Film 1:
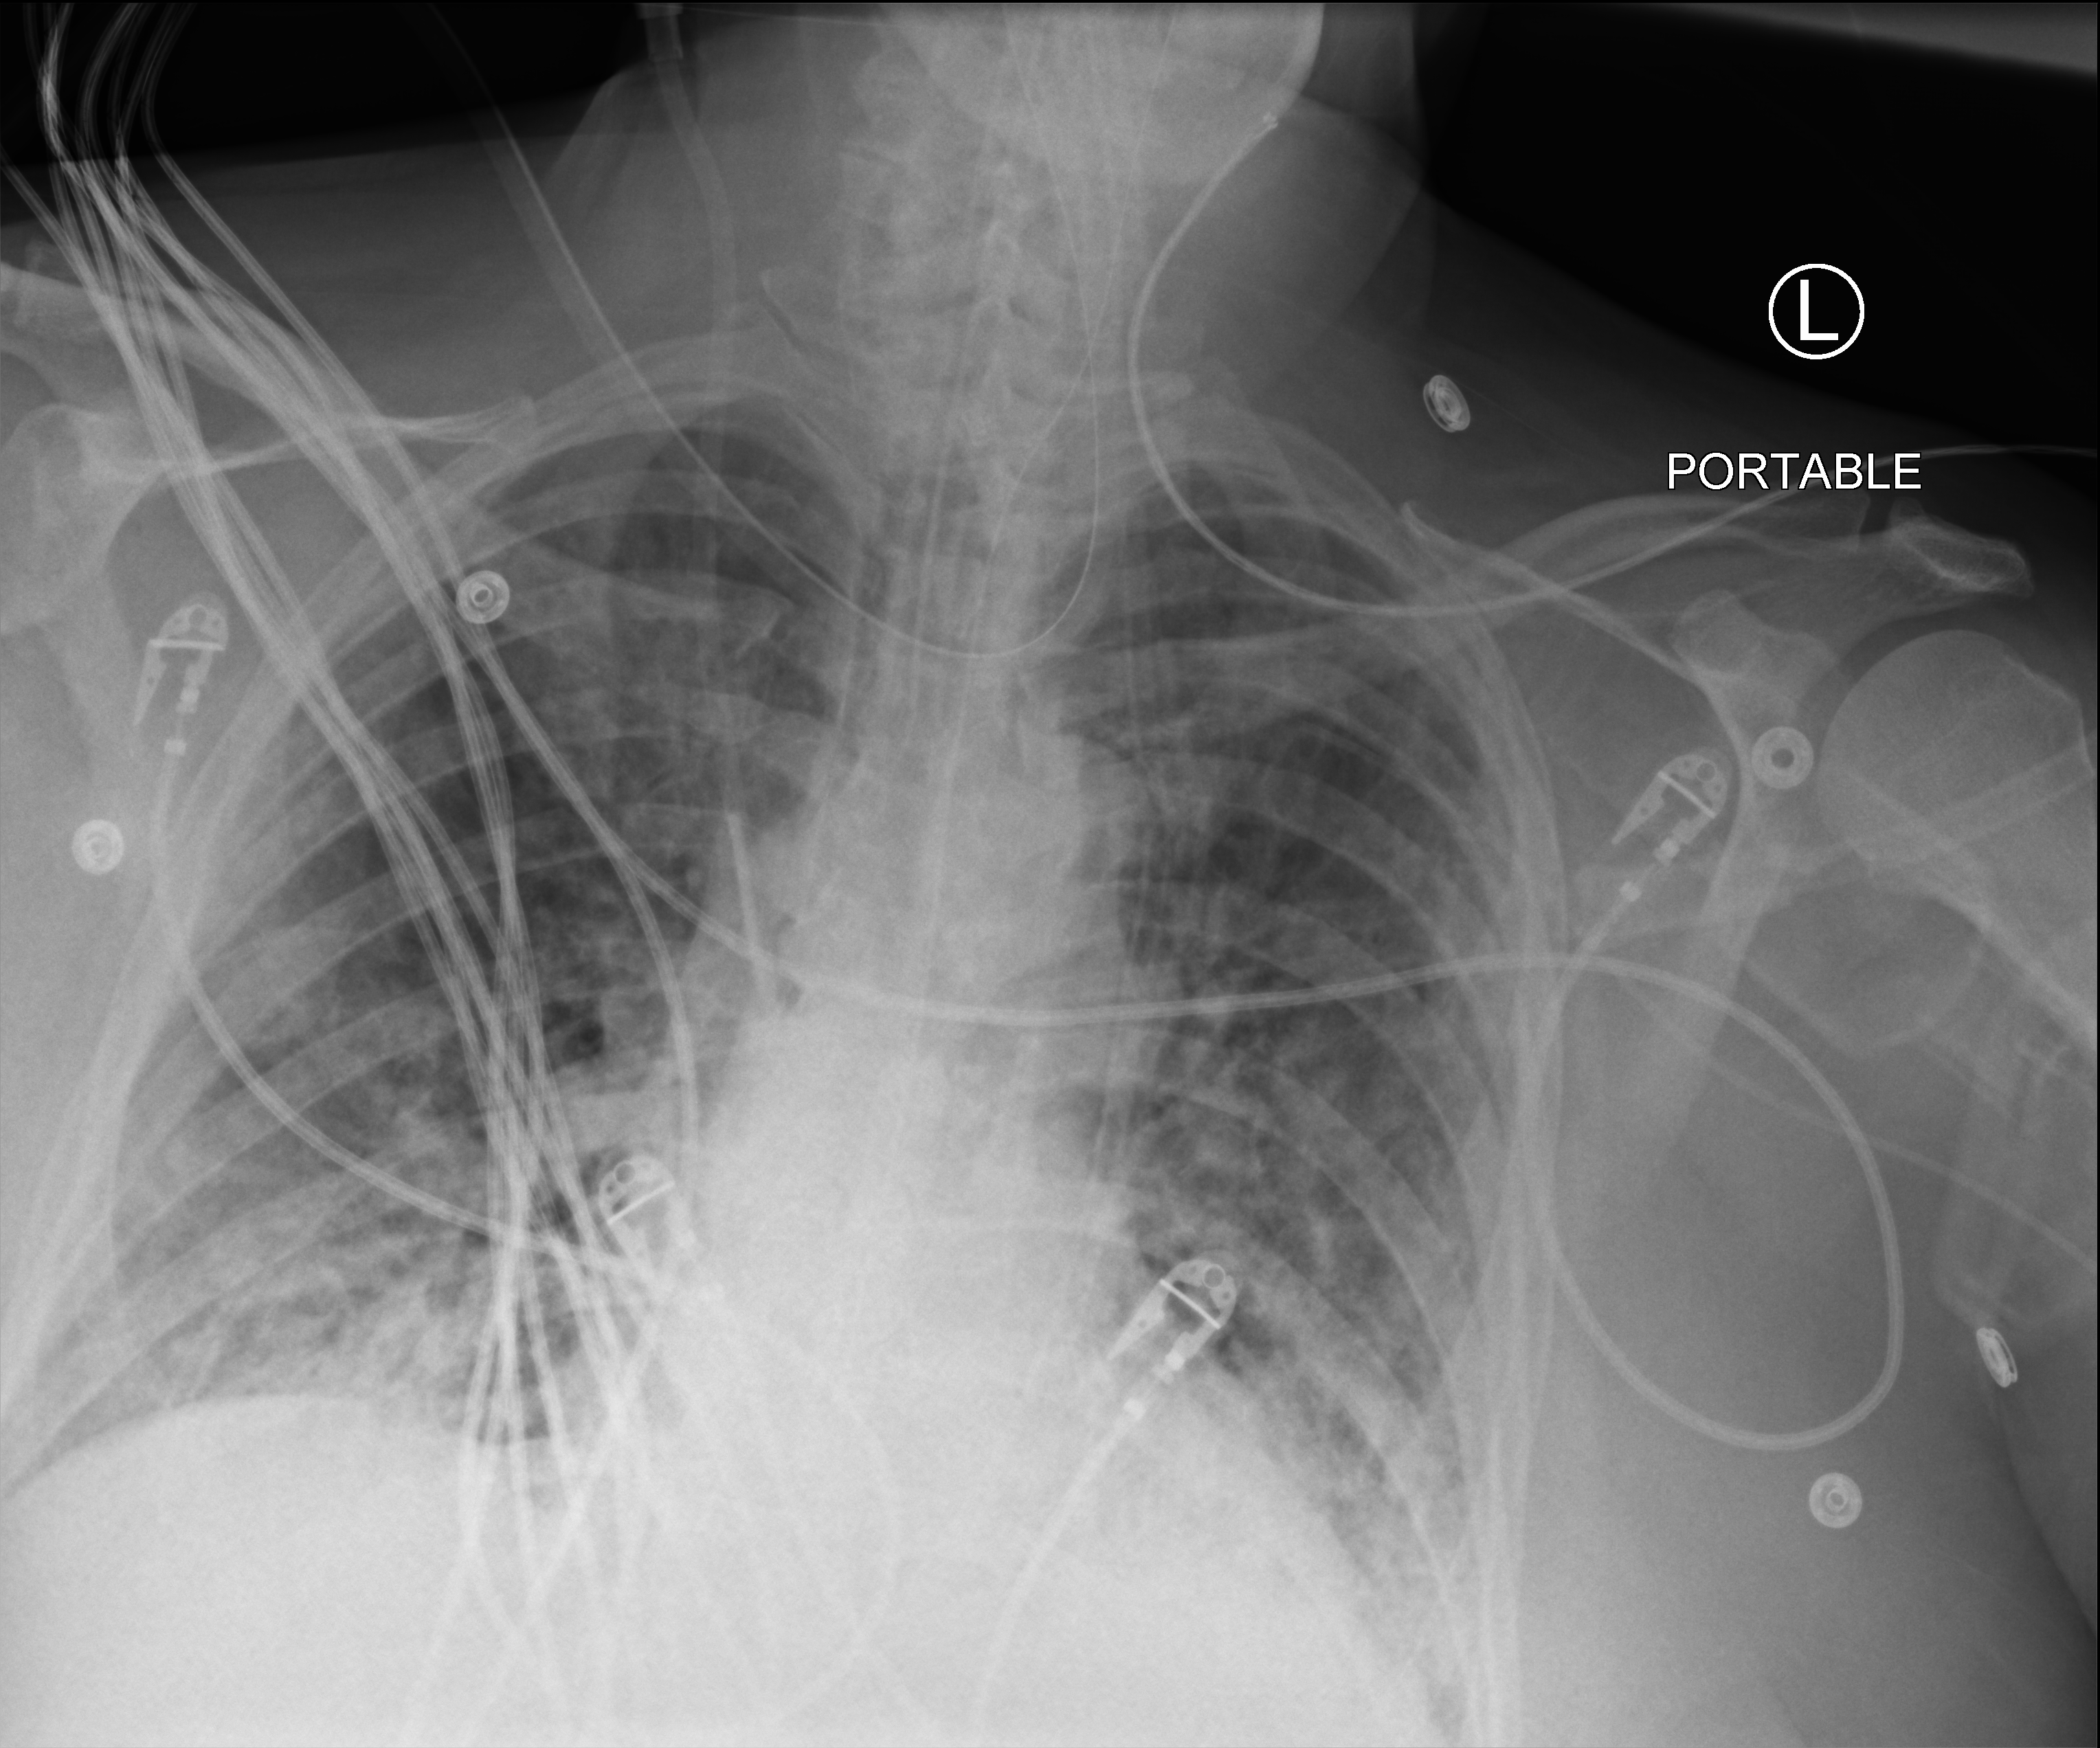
Frontal chest radiograph.
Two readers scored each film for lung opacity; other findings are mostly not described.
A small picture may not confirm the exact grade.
Right lung: one reader saw mixed opacity, mostly ground-glass, involving 51–75%; the other saw mixed opacity, mostly consolidation, involving over 75%. Left lung: one reader saw mixed opacity, mostly ground-glass, involving 51–75%; the other saw mixed opacity, mostly consolidation, involving over 75%.
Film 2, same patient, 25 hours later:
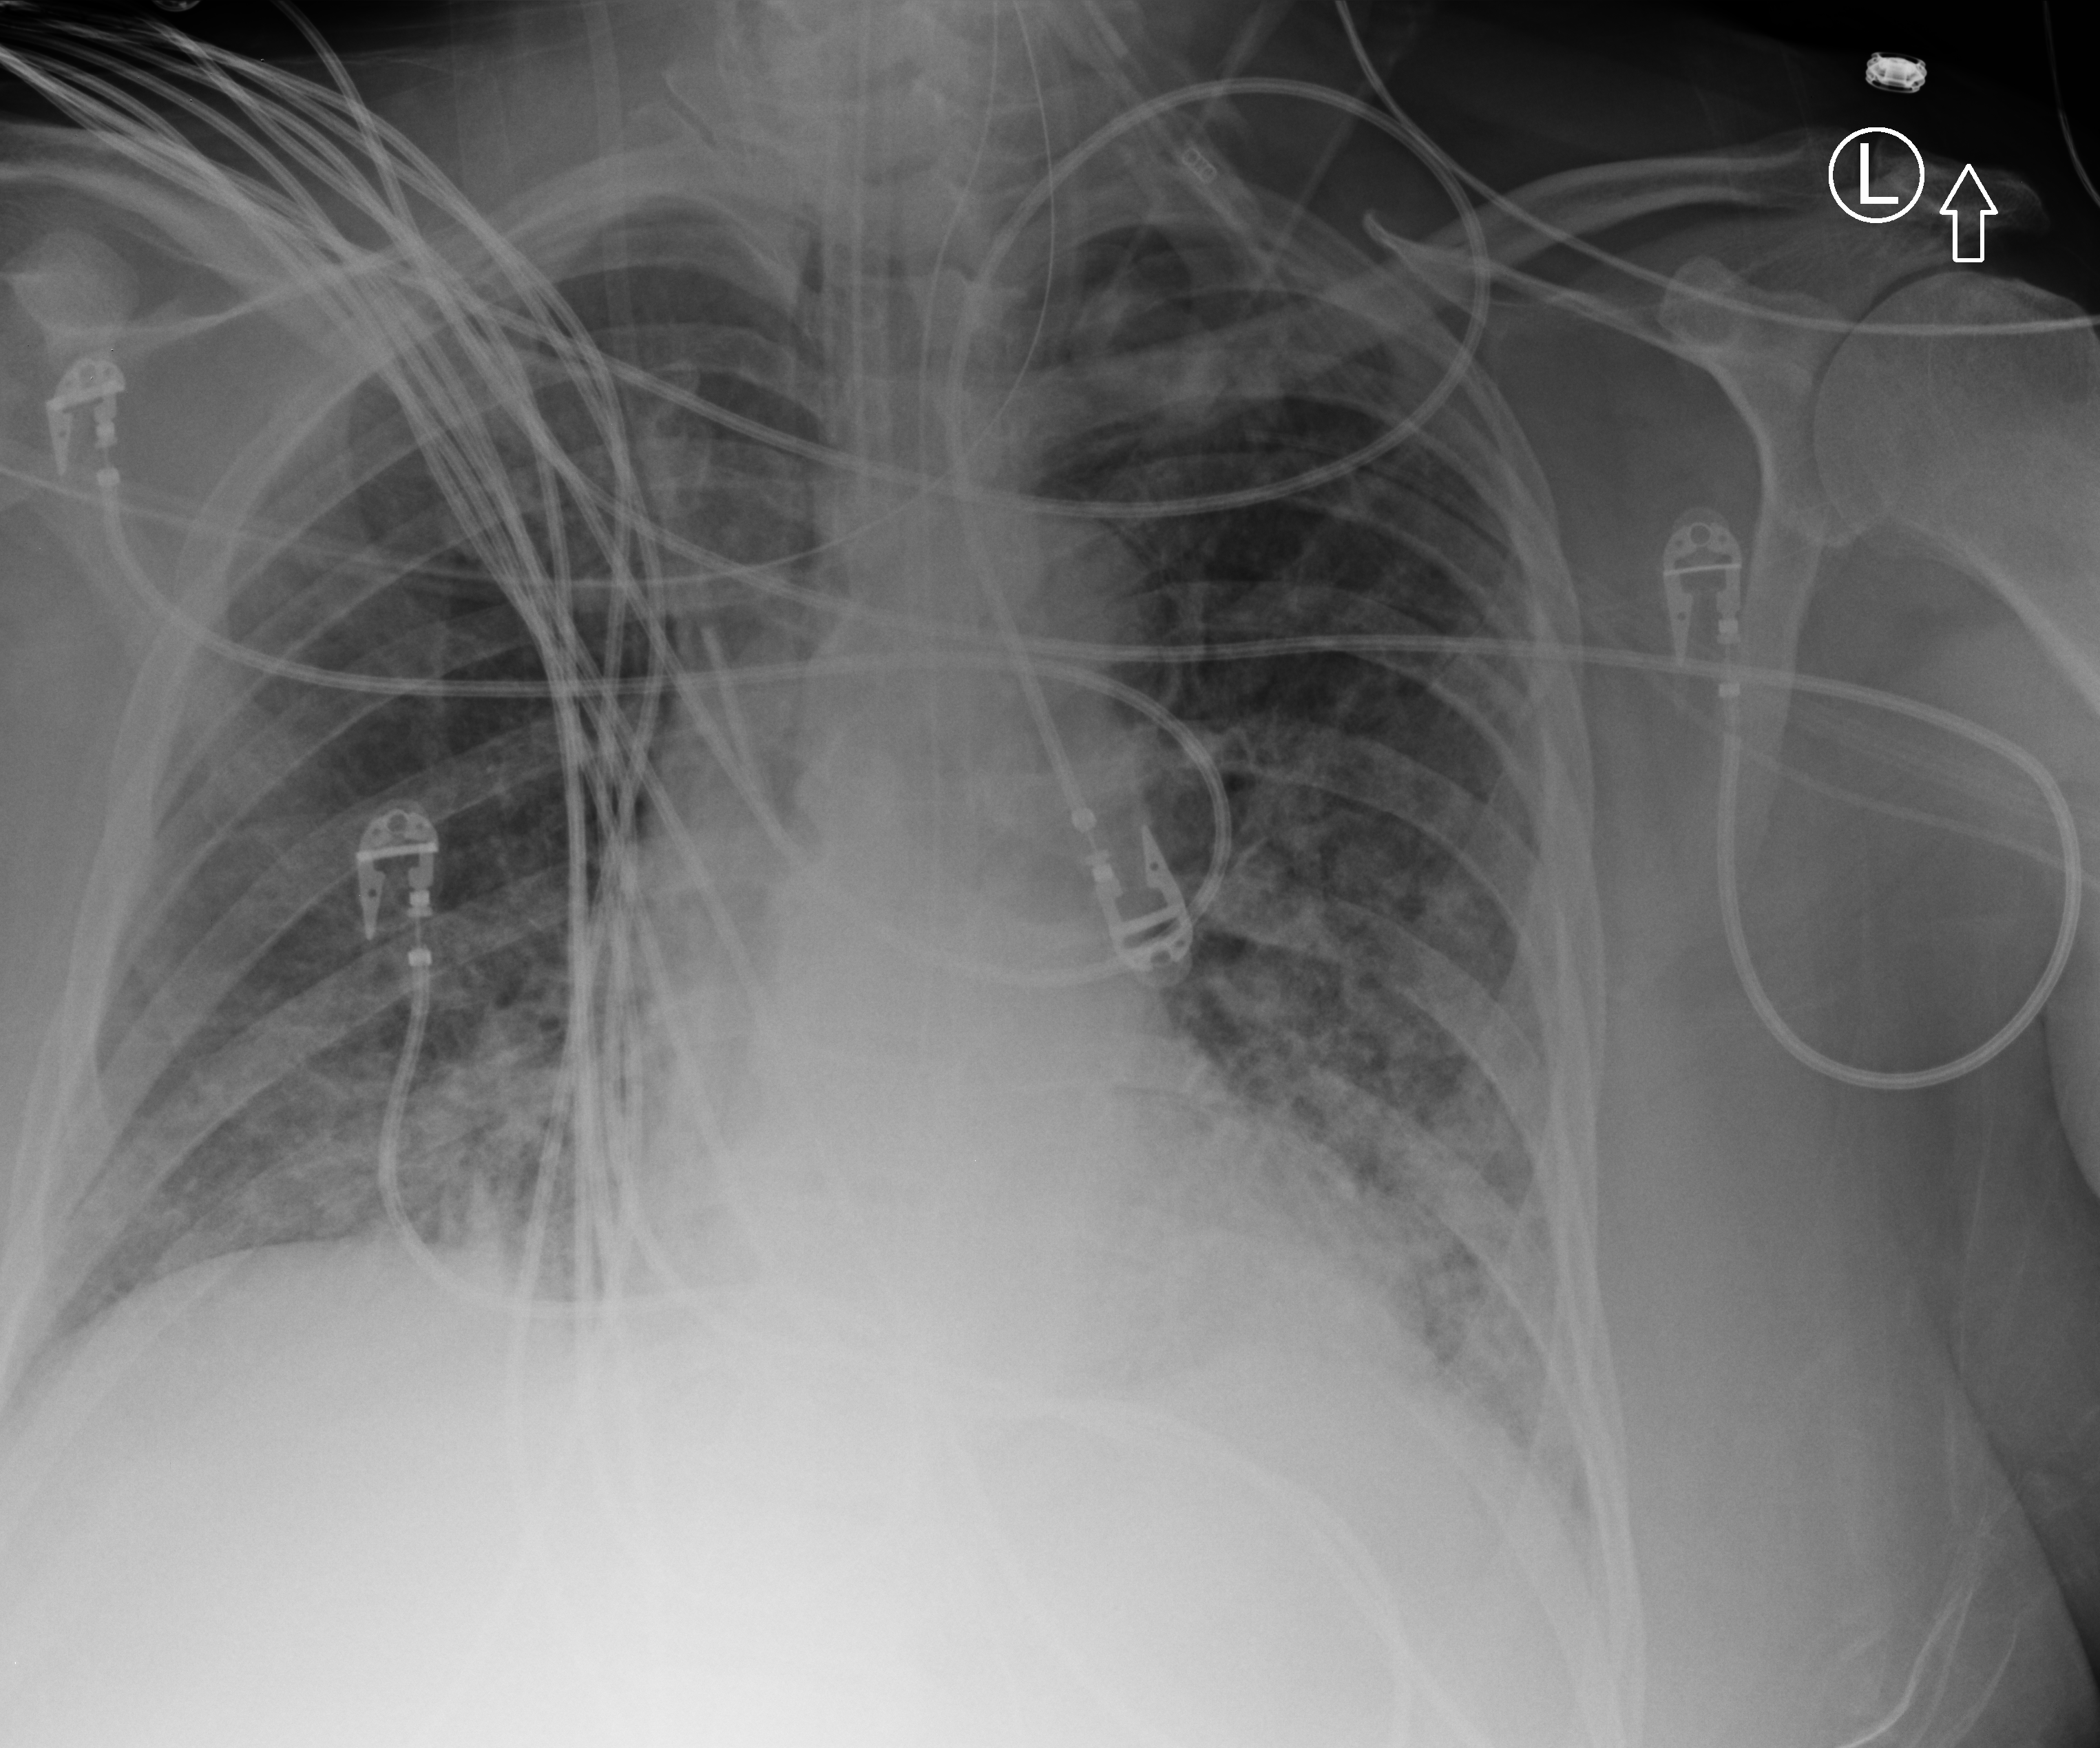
Right lung: one reader saw mixed opacity, mostly ground-glass, involving 25–50%; the other saw mixed opacity, mostly consolidation, involving 51–75%. Left lung: one reader saw mixed opacity, mostly ground-glass, involving 51–75%; the other saw mixed opacity, mostly consolidation, involving 51–75%.
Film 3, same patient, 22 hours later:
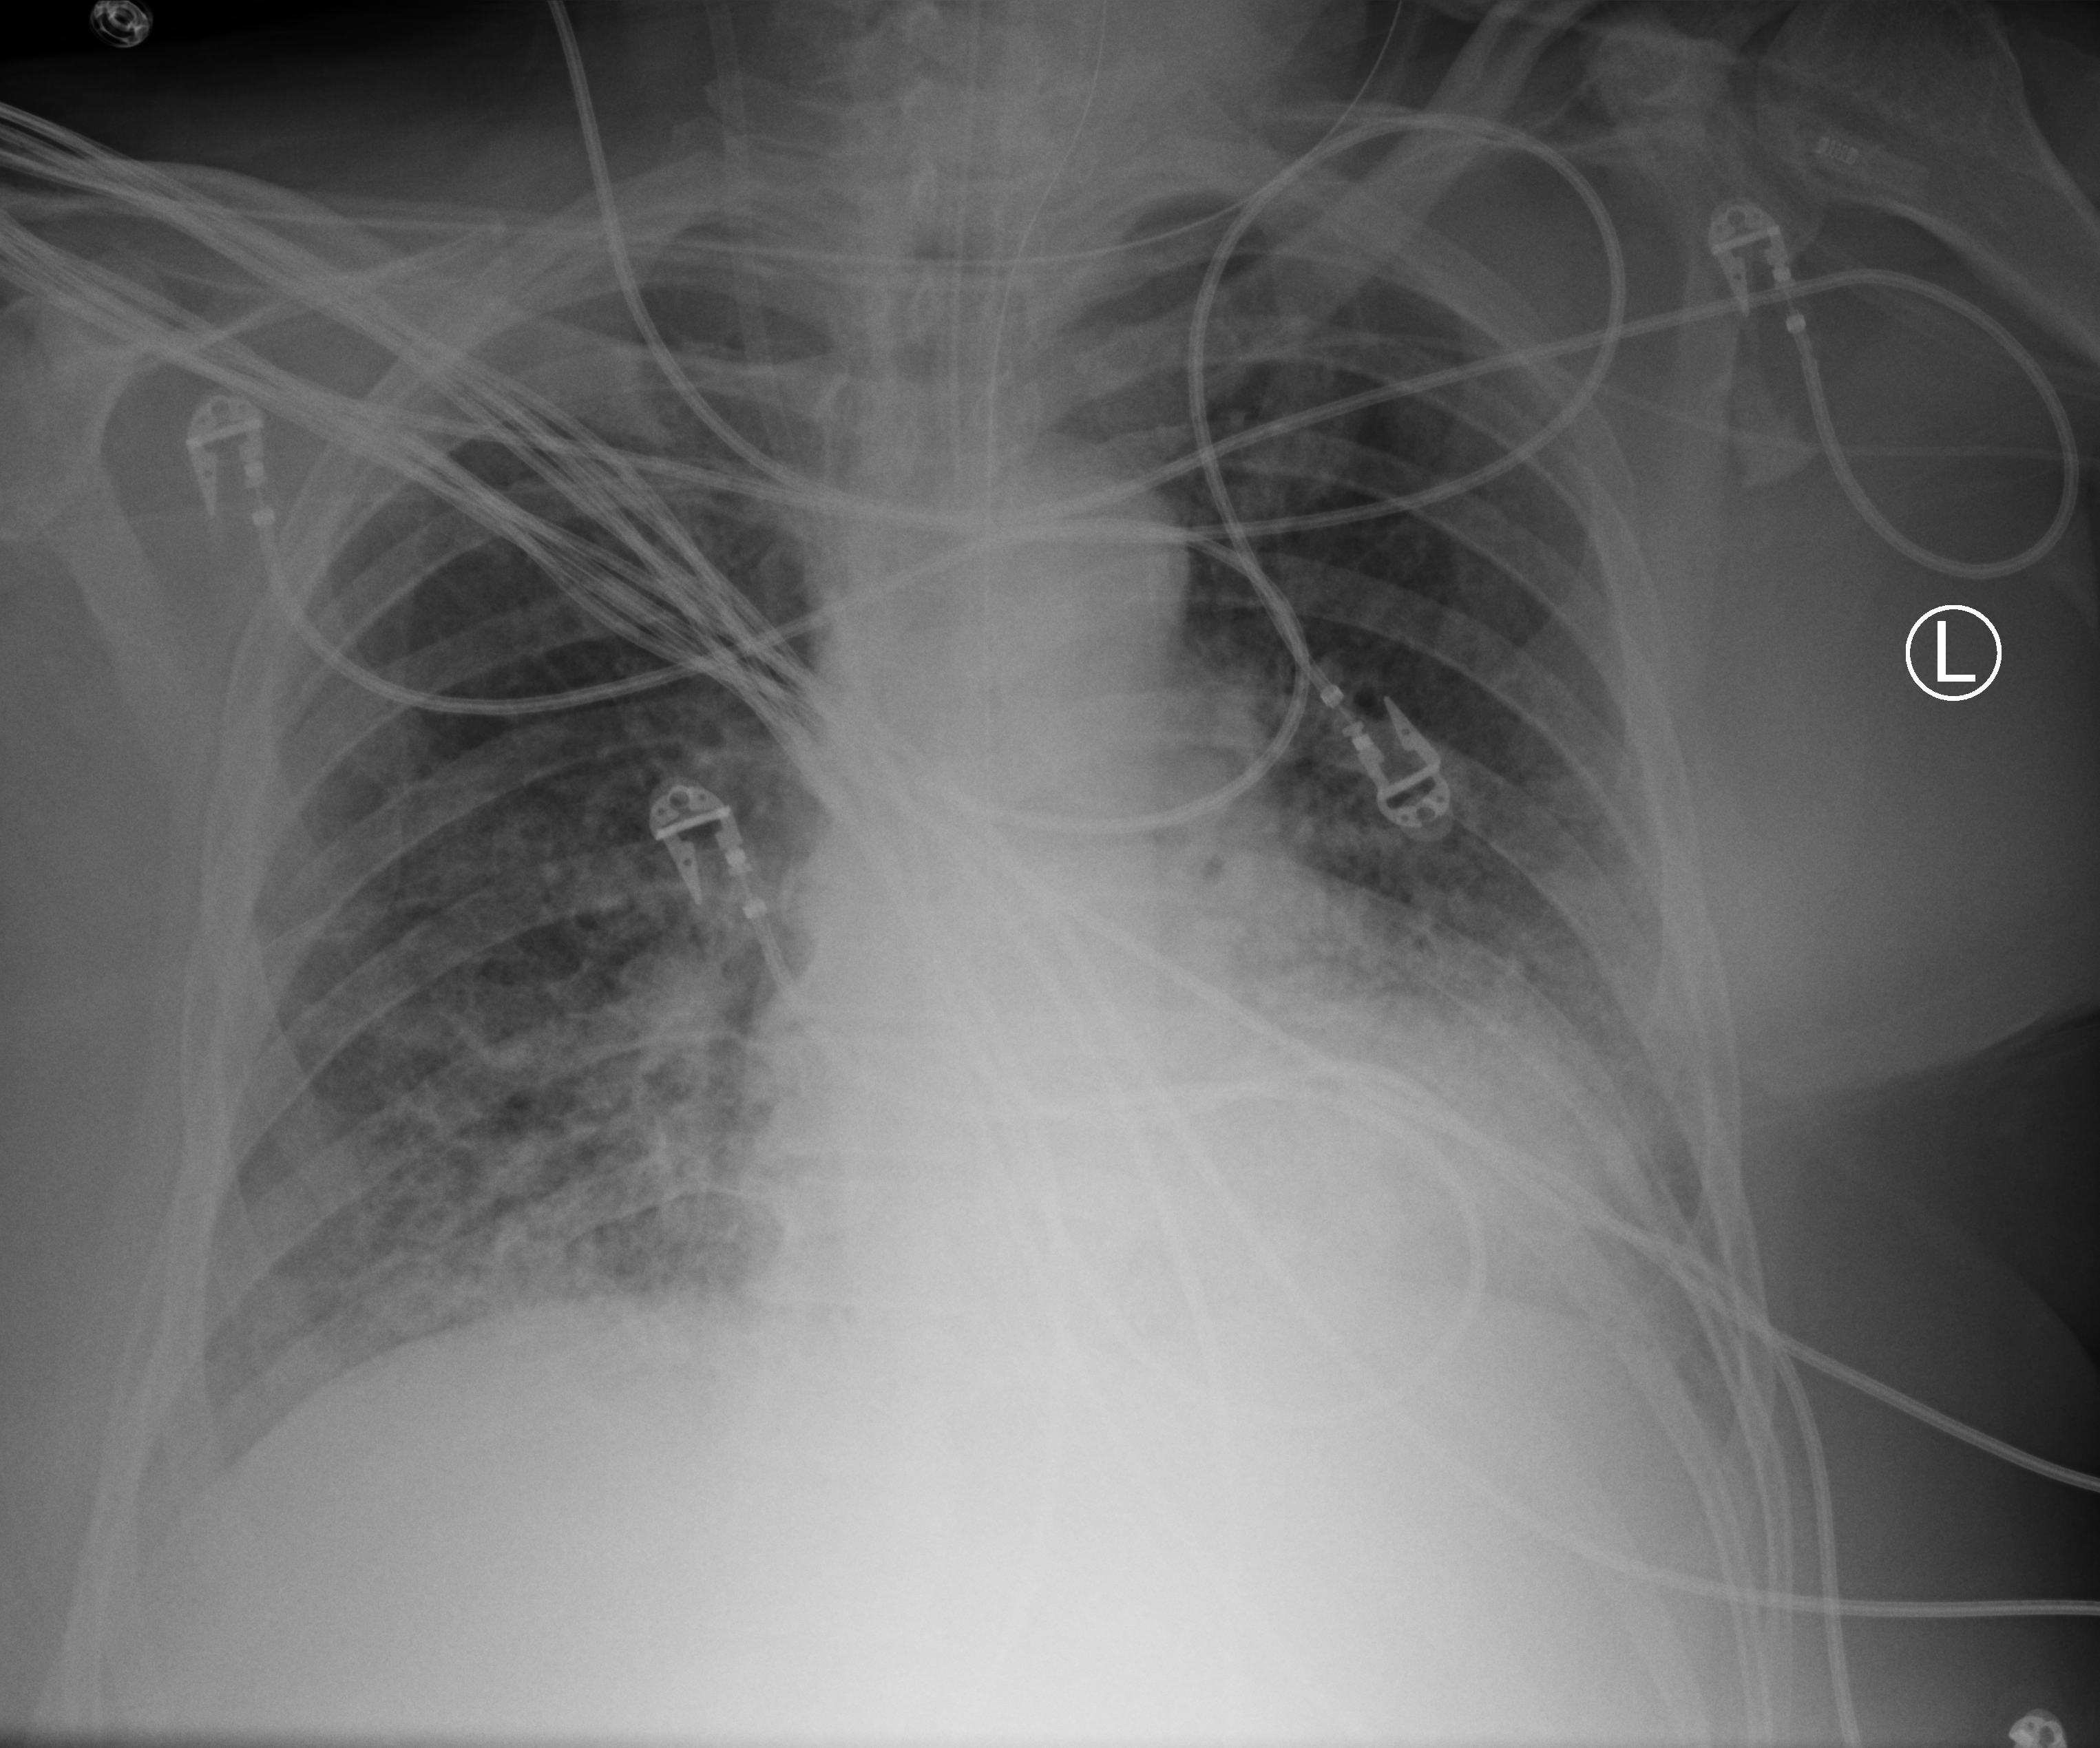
Right lung: one reader saw mixed opacity, mostly ground-glass, involving 25–50%; the other saw mixed opacity, mostly consolidation, involving 51–75%. Left lung: one reader saw mixed opacity, mostly ground-glass, involving 25–50%; the other saw mixed opacity, mostly consolidation, involving 25–50%.
From the first film to the last, mean total extent fell from 7 to 4.5 of 8.